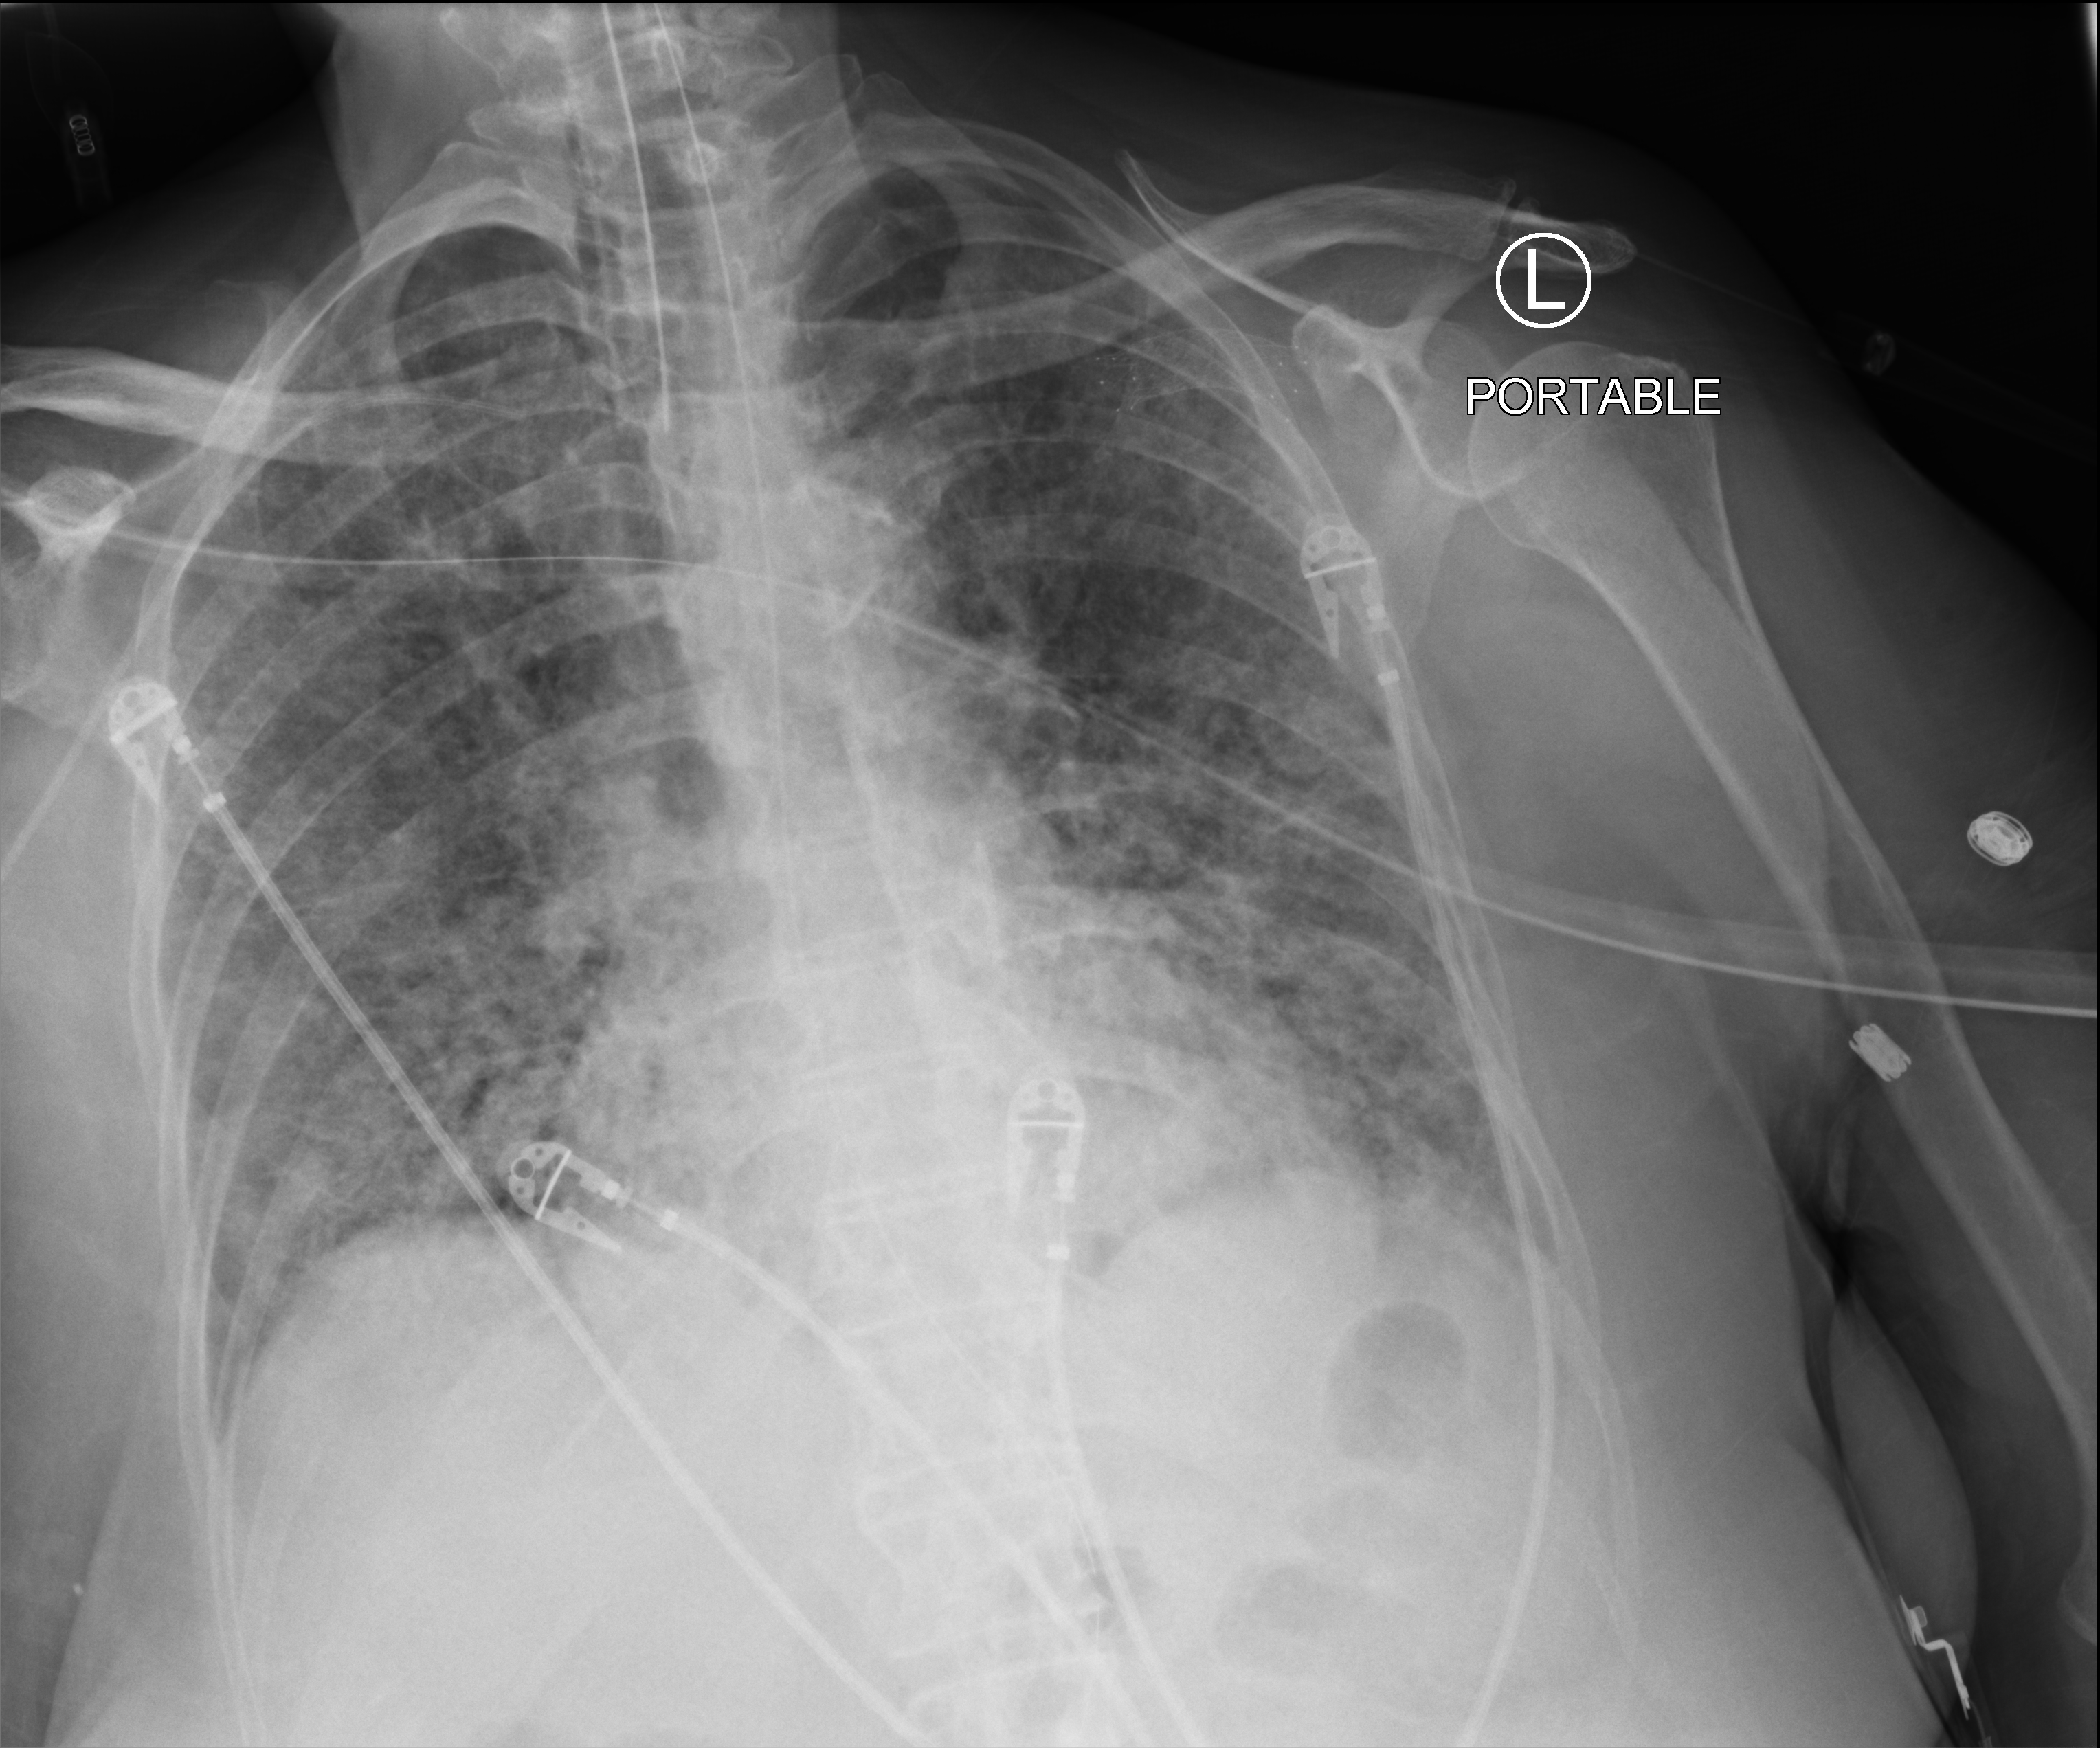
Chest X-ray, frontal view.
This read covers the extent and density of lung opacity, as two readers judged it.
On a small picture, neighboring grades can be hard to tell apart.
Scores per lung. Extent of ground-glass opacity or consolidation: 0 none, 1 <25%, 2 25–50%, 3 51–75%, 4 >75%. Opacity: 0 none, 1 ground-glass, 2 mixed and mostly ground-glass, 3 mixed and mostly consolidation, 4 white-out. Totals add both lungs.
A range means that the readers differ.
Right lung extent 4, opacity 3; left lung extent 4, opacity 3. Mean totals: extent 8 of 8, opacity 6 of 8.